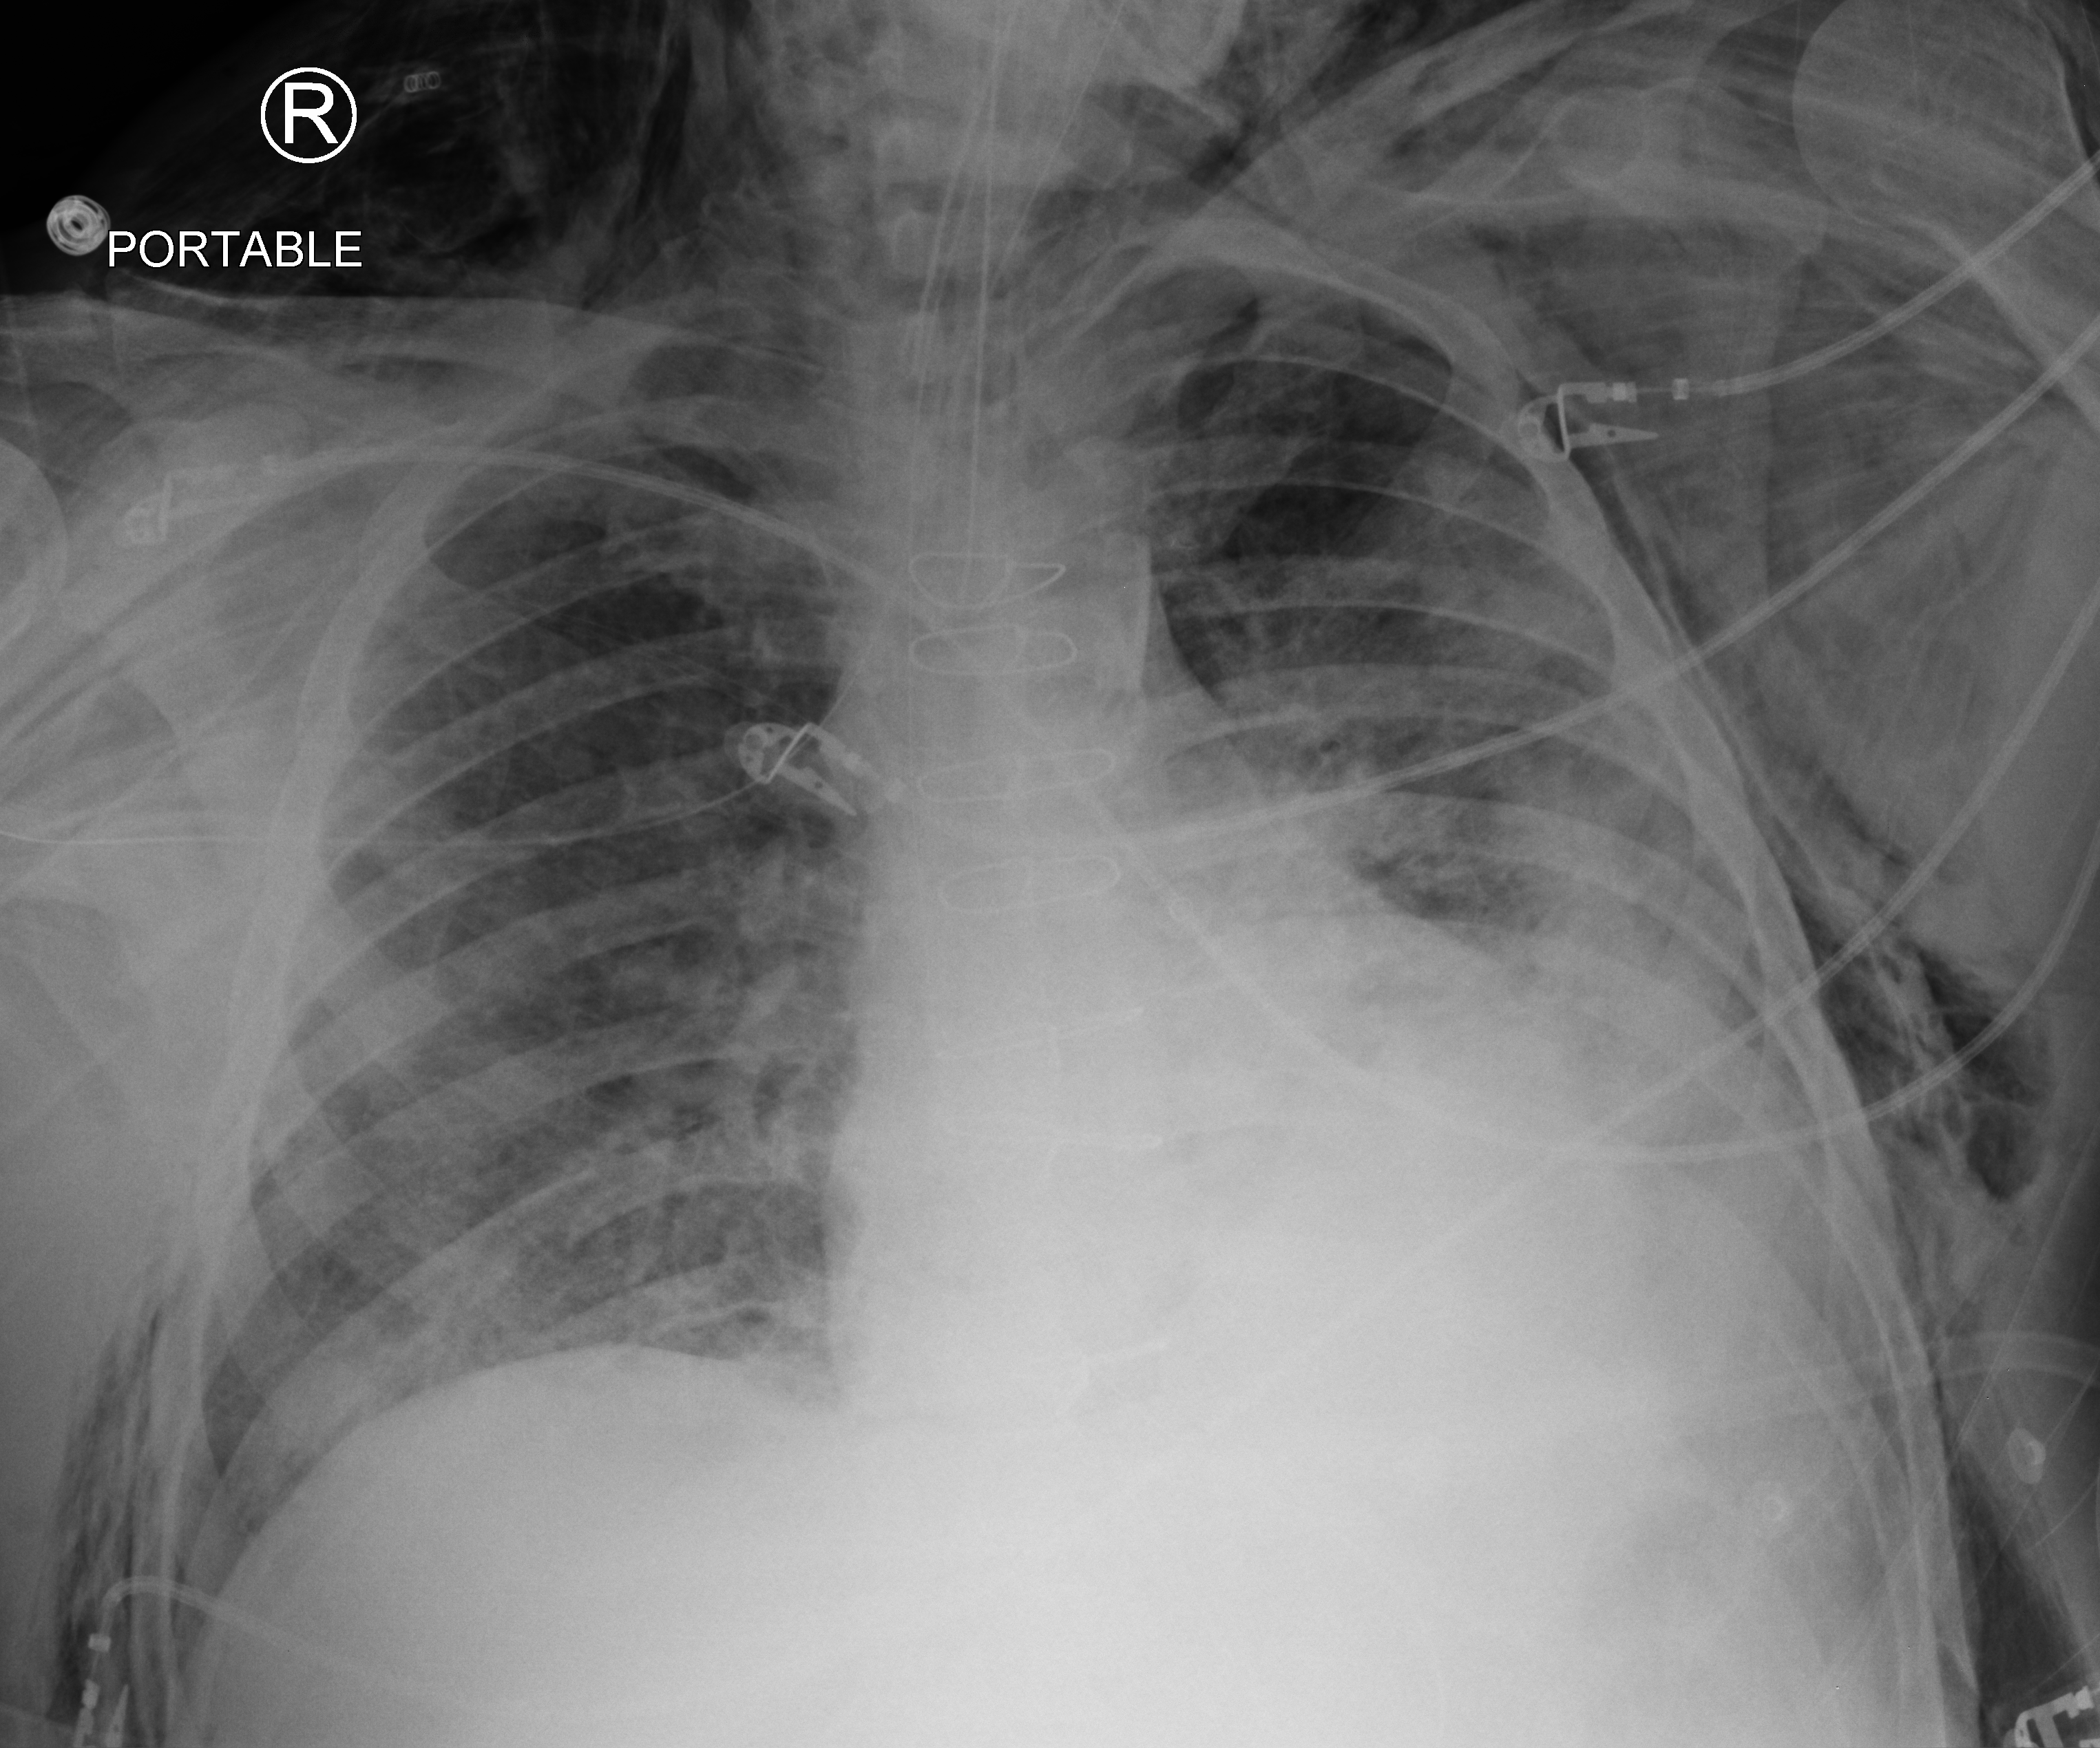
Chest X-ray, frontal view.
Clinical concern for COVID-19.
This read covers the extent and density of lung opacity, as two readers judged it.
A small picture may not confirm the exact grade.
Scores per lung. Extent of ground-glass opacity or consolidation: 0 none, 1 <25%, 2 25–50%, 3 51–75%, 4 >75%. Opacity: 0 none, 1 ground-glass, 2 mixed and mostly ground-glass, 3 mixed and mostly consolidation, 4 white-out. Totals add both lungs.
Reader 1: extent right 2, left 3 (total 5); opacity right 1, left 3 (total 4).
Reader 2: extent right 1, left 3 (total 4); opacity right 1, left 3 (total 4).